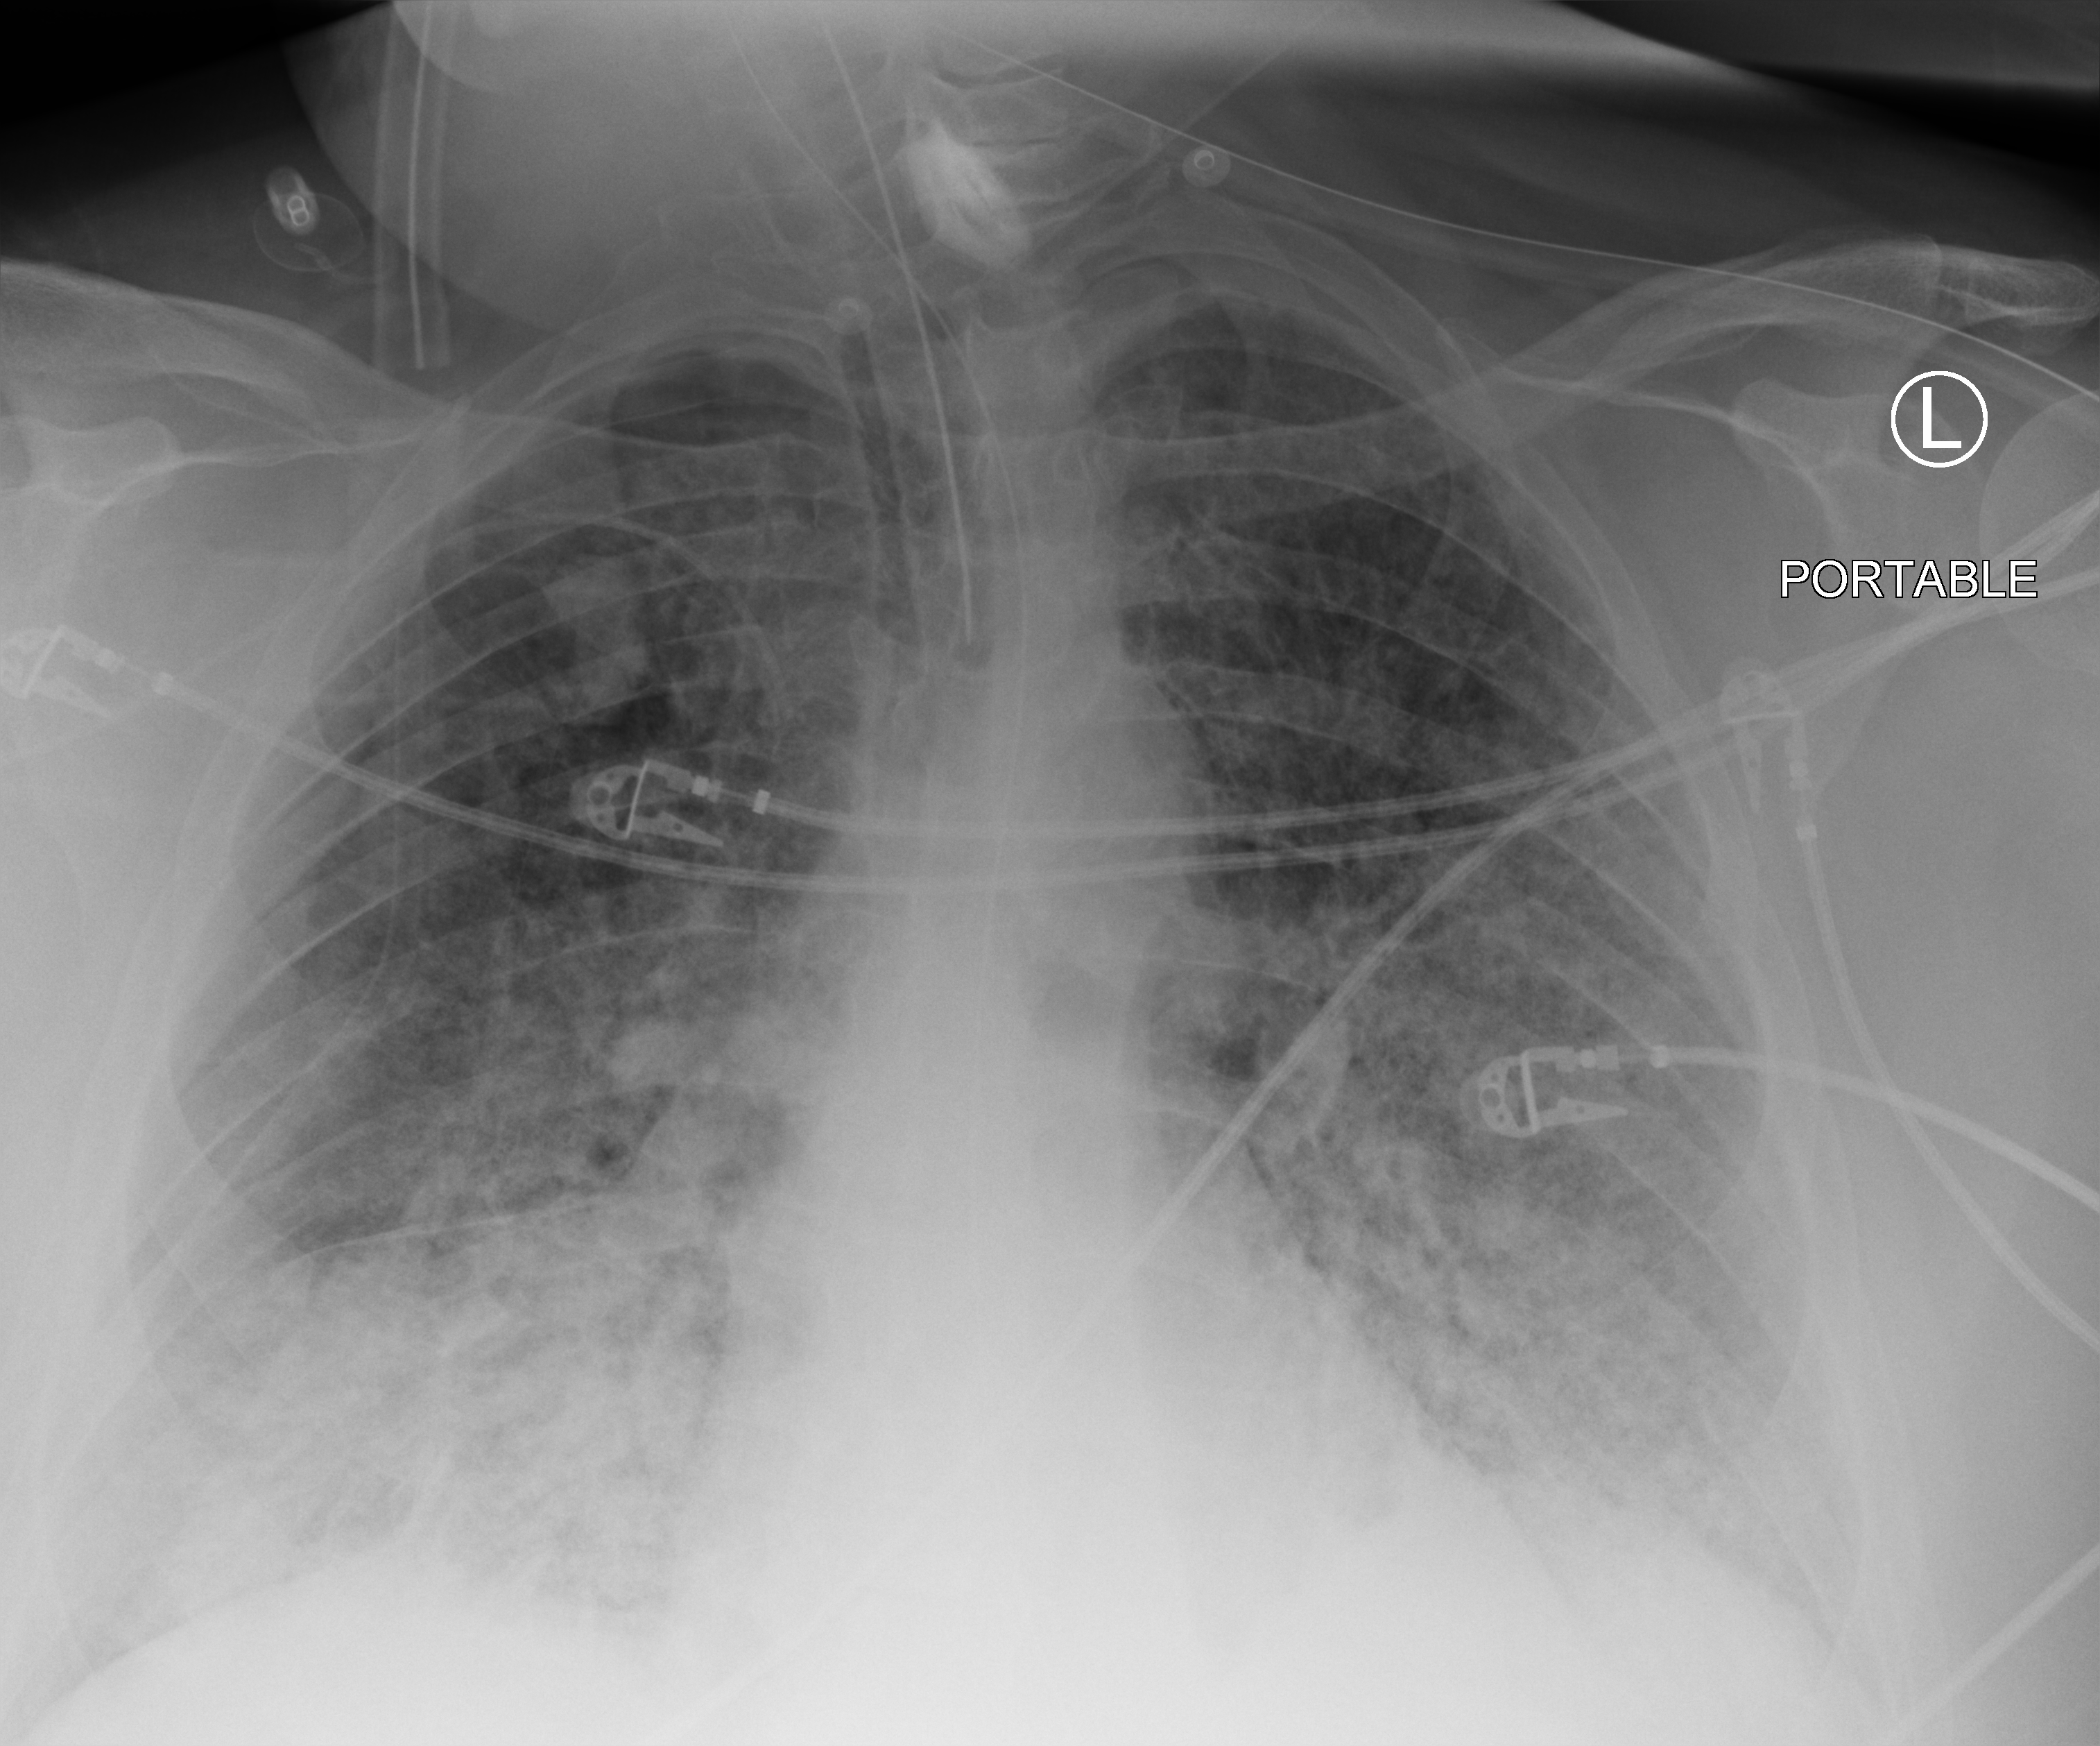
Frontal chest radiograph.
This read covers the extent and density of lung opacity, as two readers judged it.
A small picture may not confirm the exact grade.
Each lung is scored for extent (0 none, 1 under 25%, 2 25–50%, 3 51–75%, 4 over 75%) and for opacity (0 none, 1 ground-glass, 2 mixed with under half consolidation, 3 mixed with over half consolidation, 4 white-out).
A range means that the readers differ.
Right lung extent 3, opacity 3; left lung extent 3, opacity 2–3. Mean totals: extent 6 of 8, opacity 5.5 of 8.